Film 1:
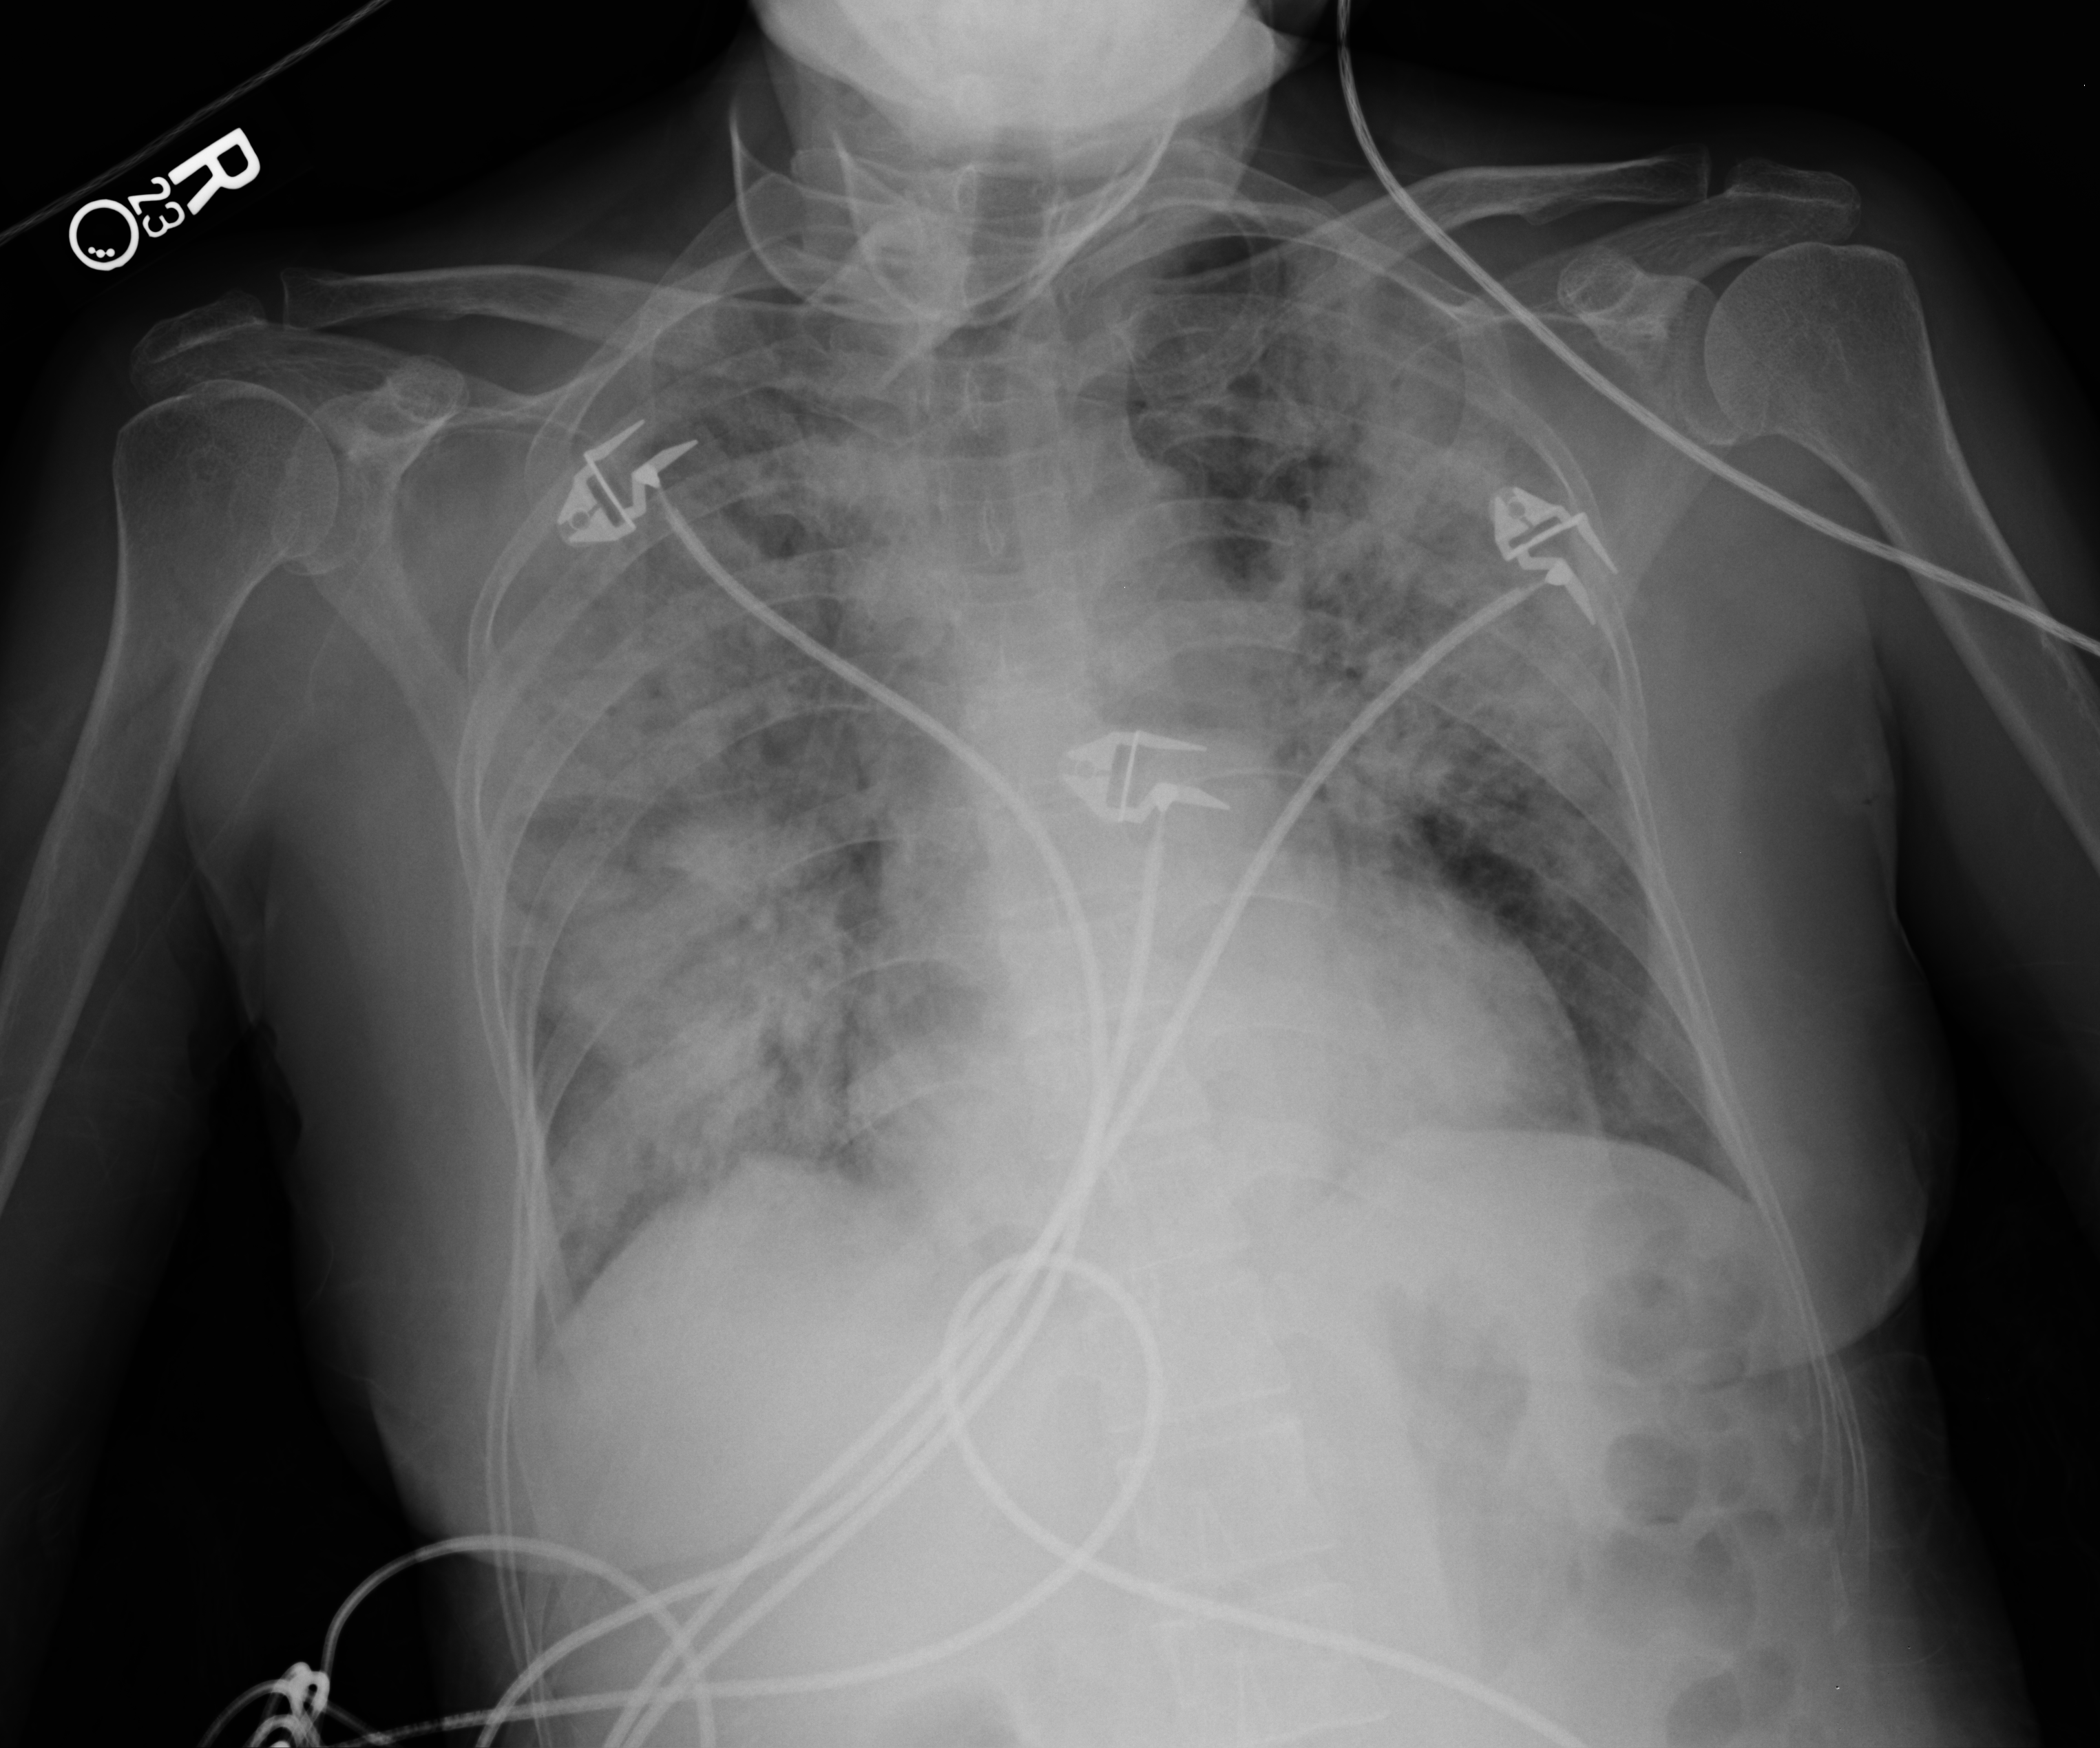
Frontal chest radiograph.
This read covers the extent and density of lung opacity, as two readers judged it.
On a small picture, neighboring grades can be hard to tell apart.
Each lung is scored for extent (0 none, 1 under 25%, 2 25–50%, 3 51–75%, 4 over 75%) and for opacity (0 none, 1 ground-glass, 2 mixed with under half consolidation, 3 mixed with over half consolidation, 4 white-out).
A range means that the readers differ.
Right lung extent 4, opacity 4; left lung extent 4, opacity 3. Mean totals: extent 8 of 8, opacity 7 of 8.
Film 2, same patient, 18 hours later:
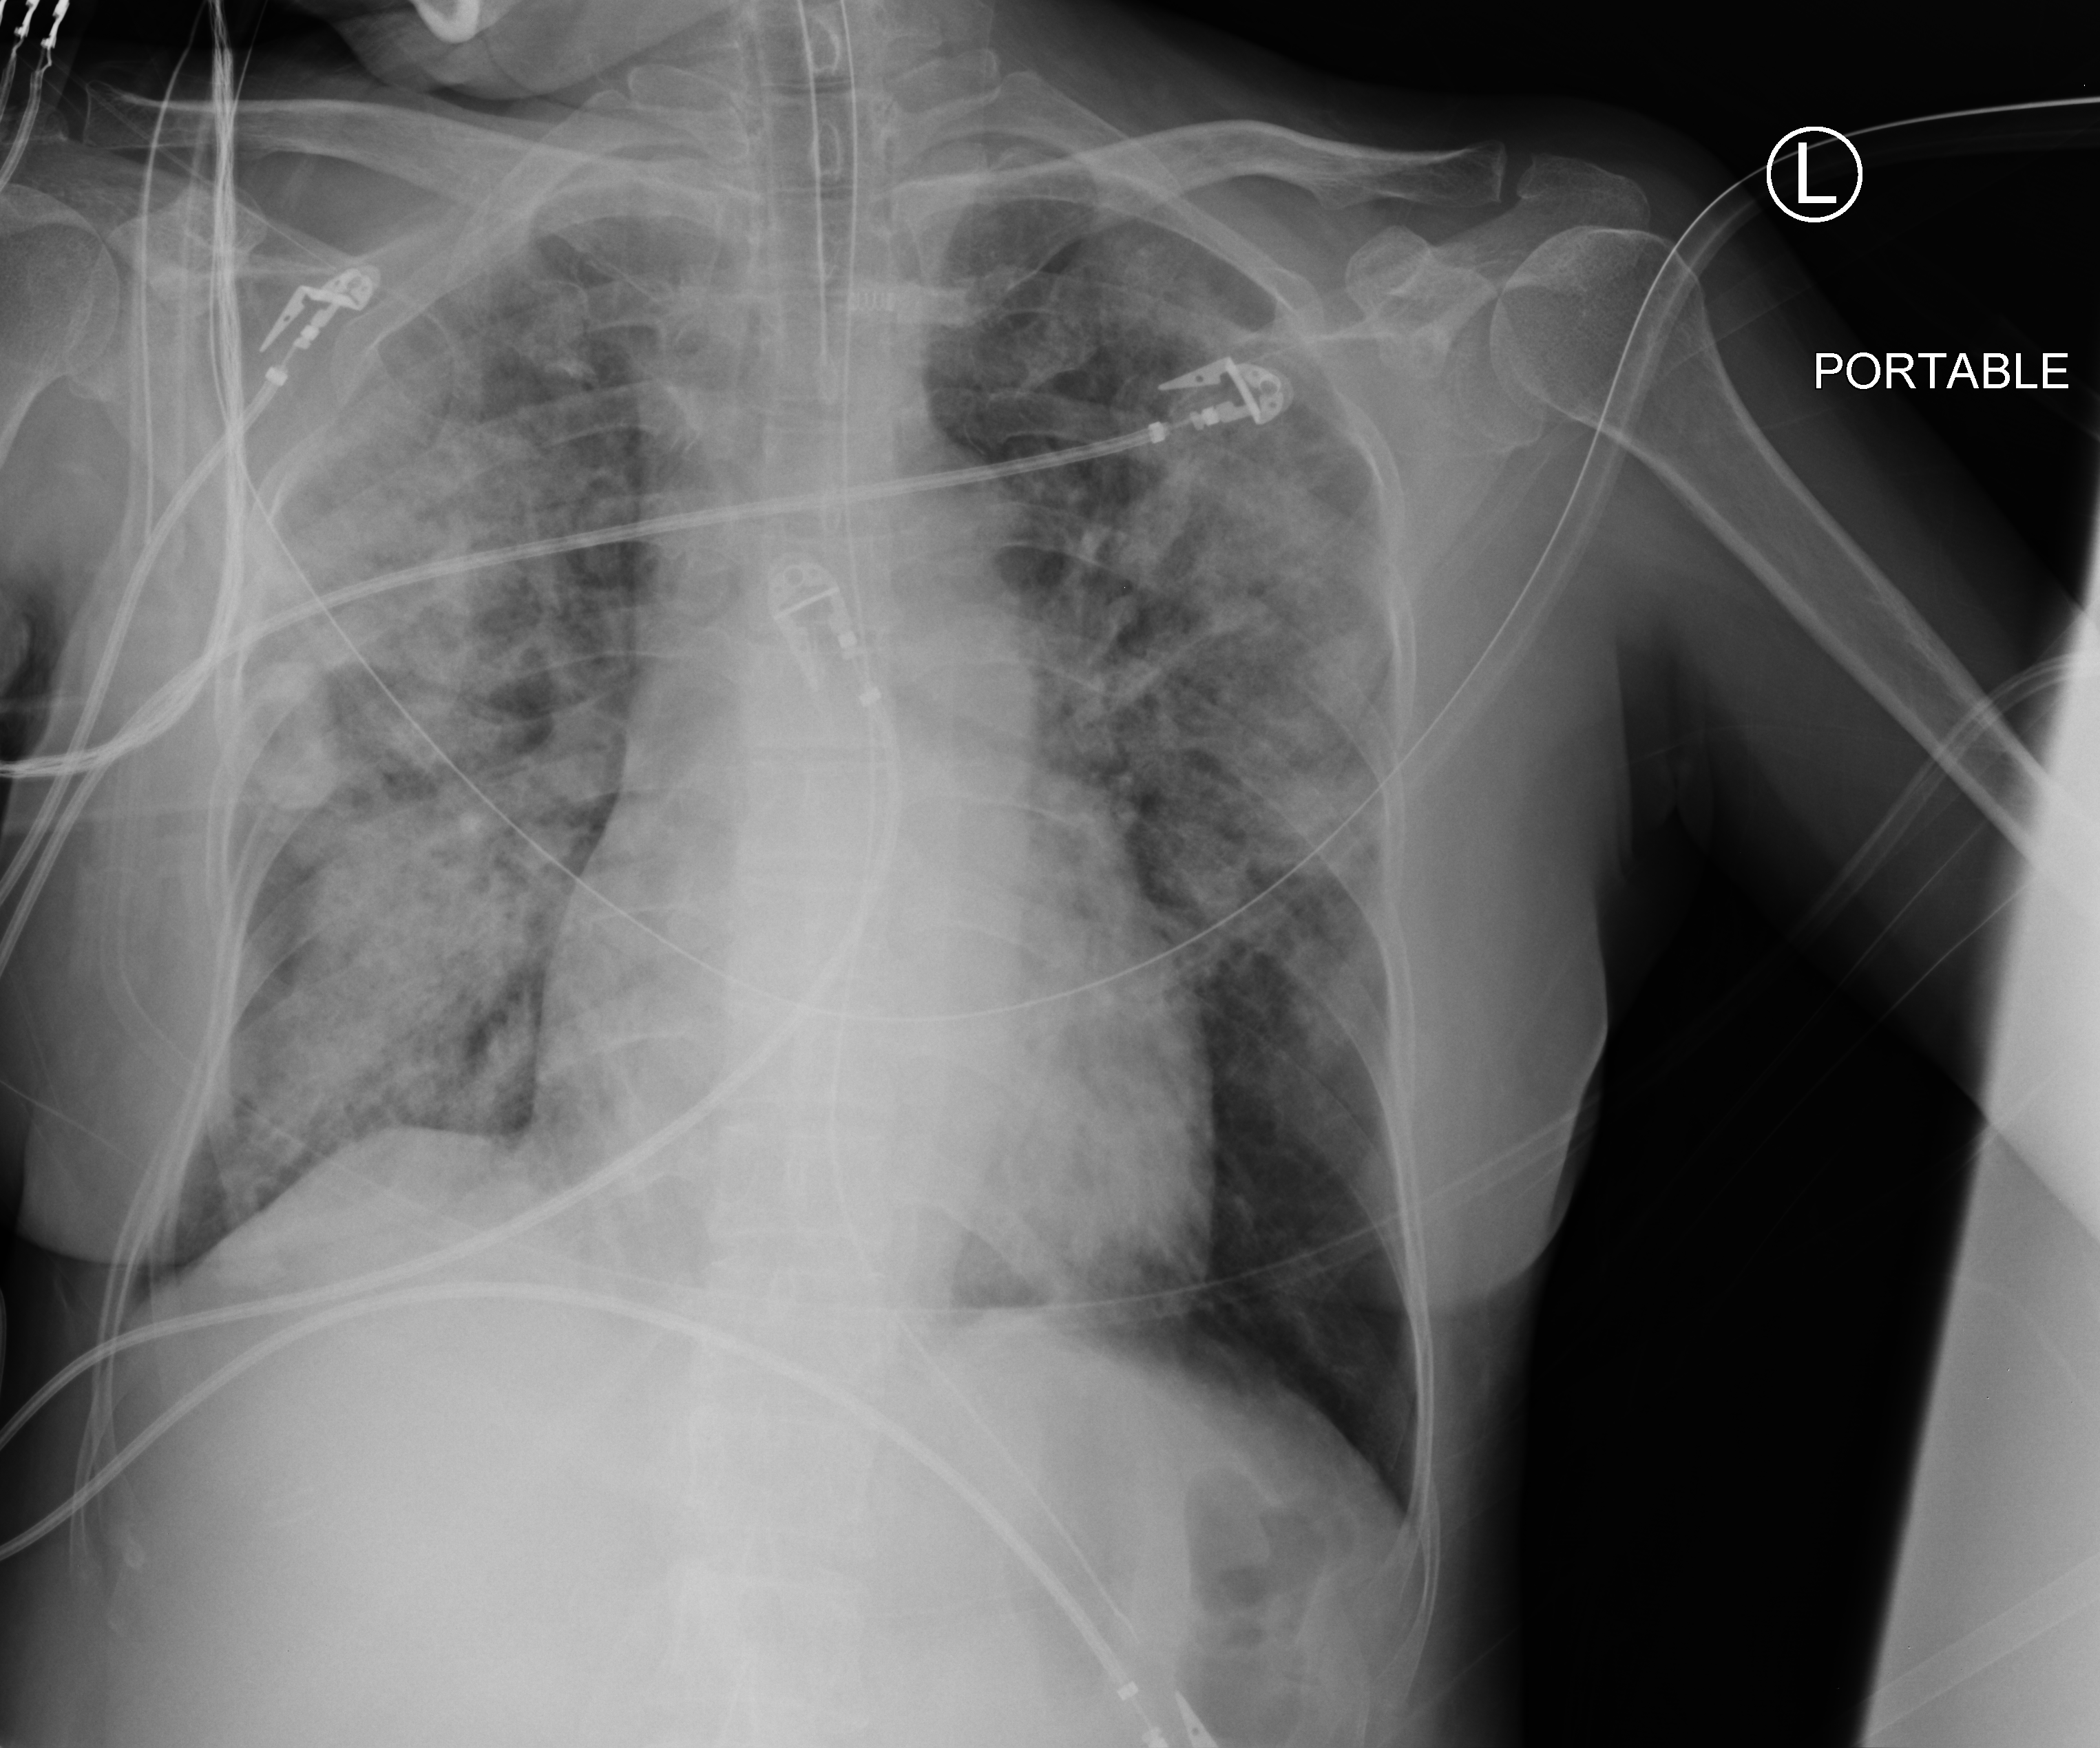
Right lung extent 4, opacity 4; left lung extent 4, opacity 3. Mean totals: extent 8 of 8, opacity 7 of 8.
The first and last films have the same mean total extent, 8 of 8.